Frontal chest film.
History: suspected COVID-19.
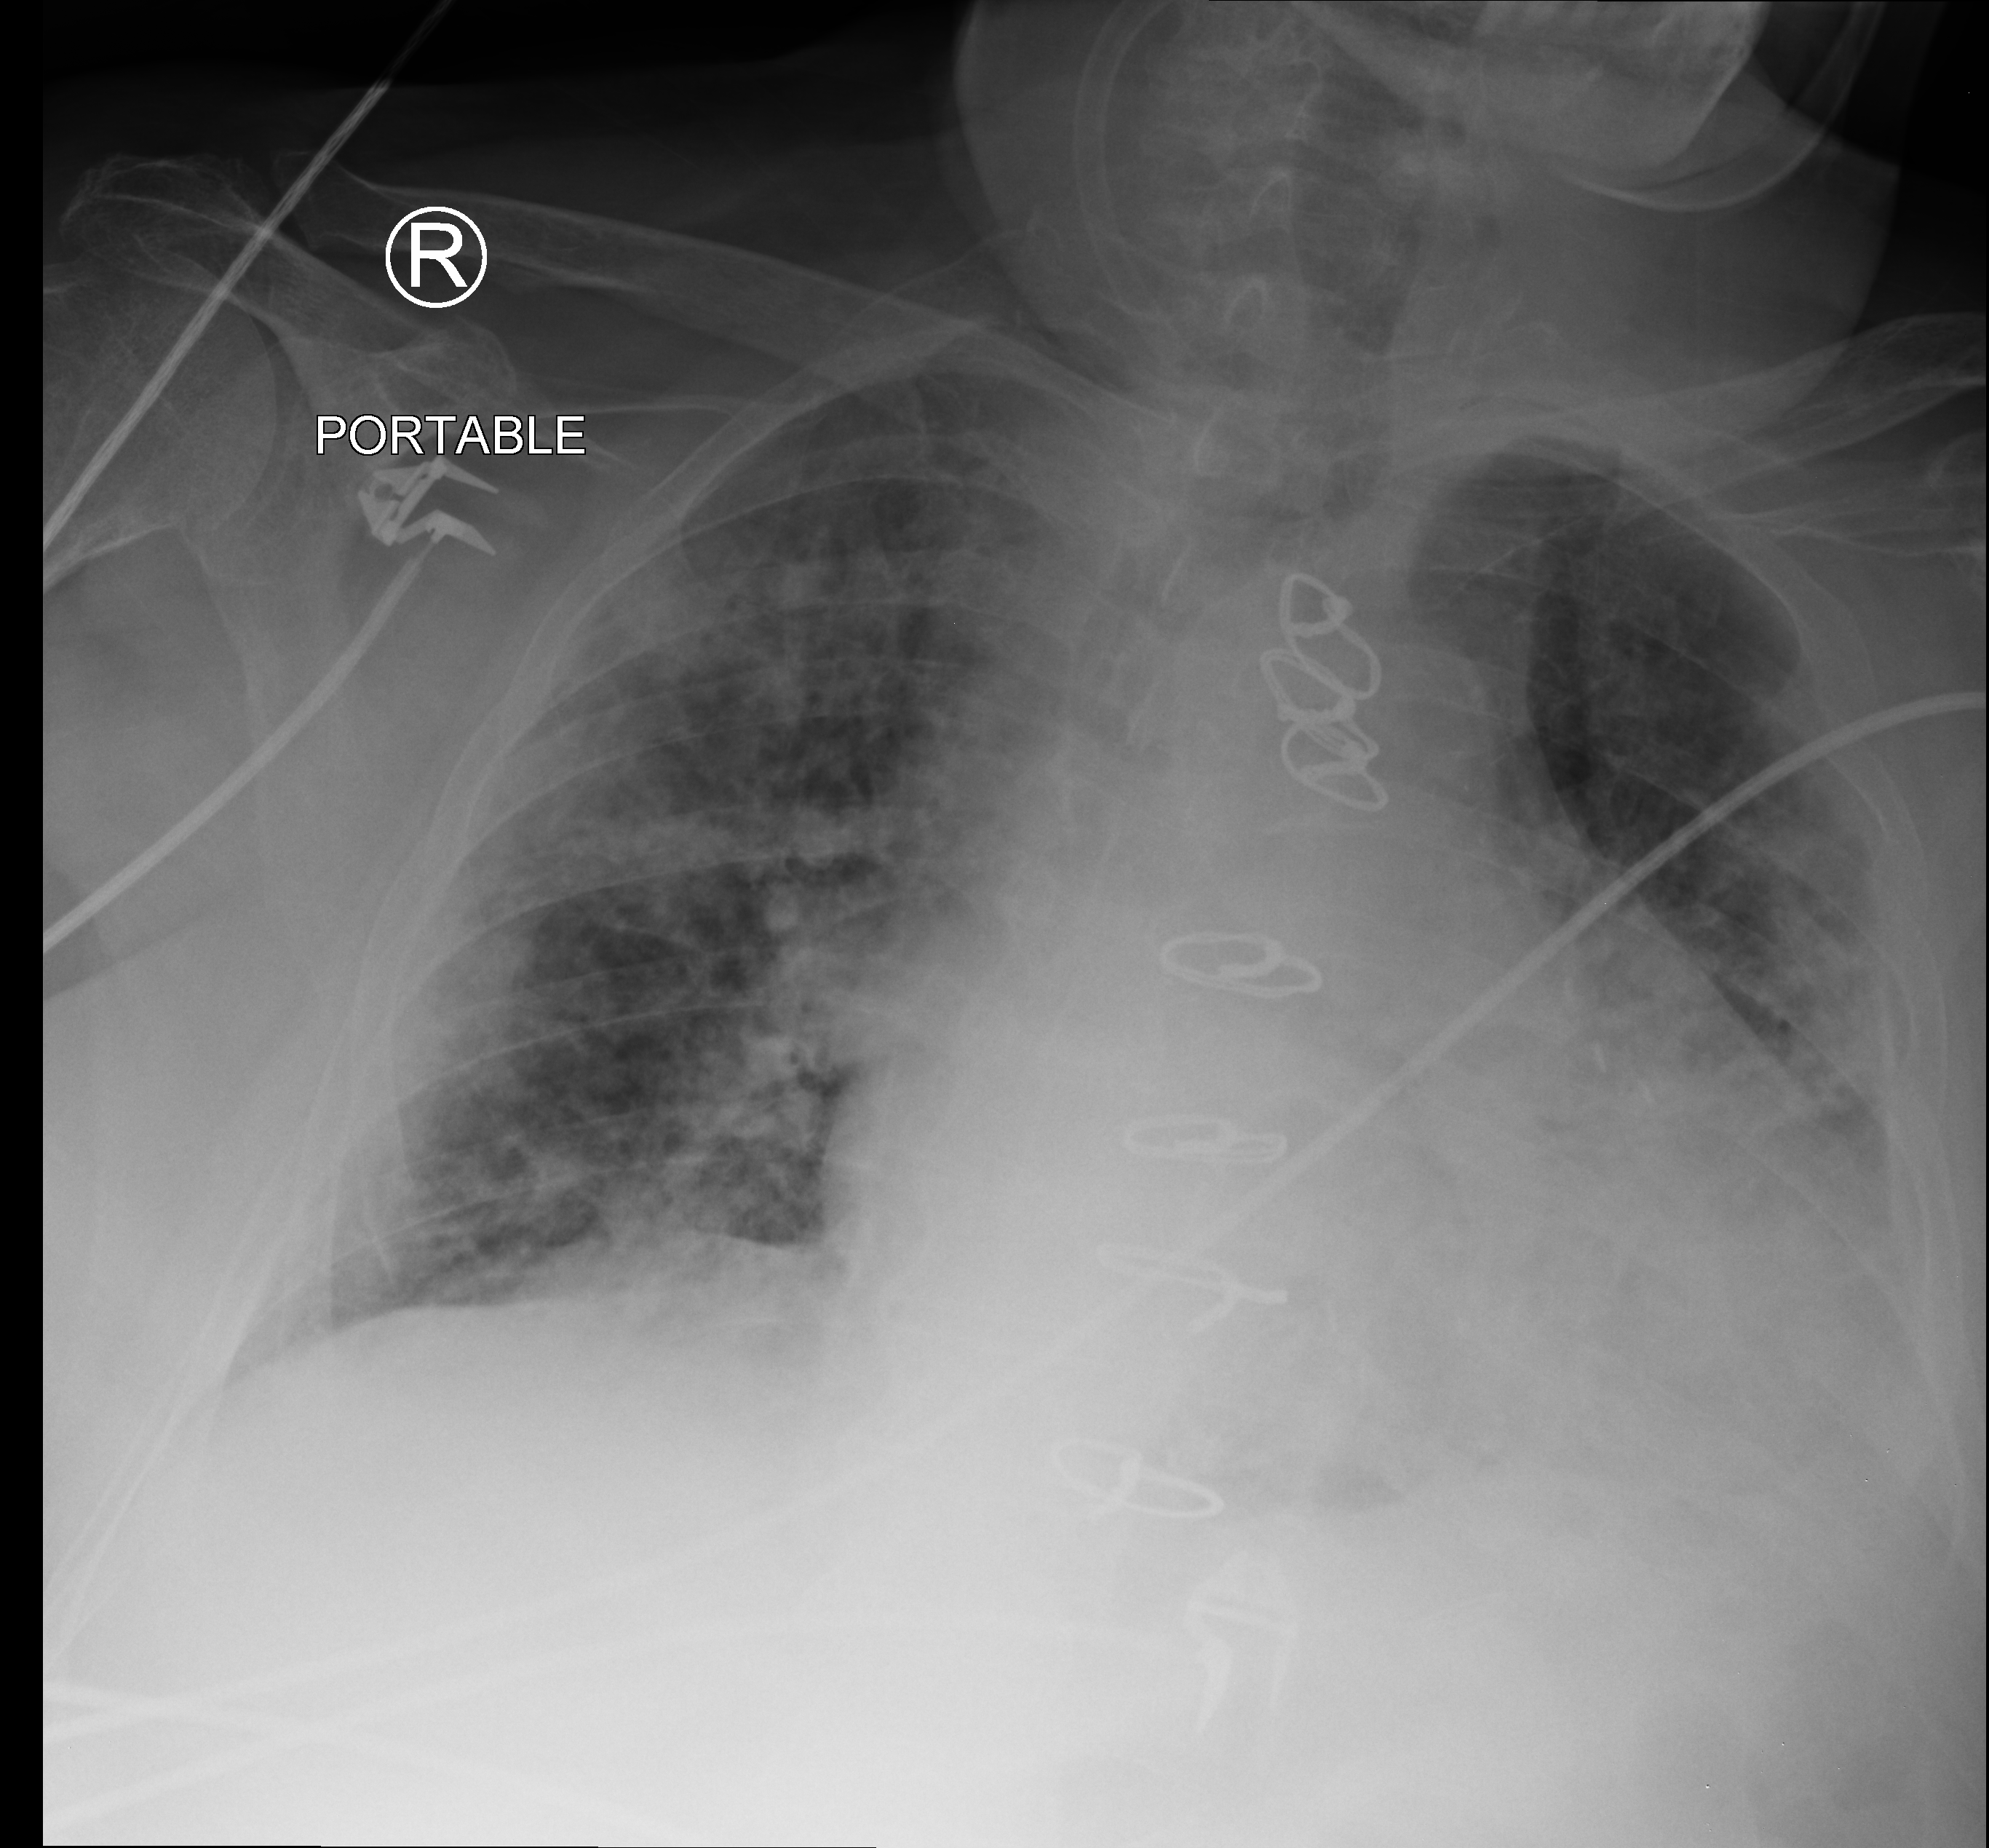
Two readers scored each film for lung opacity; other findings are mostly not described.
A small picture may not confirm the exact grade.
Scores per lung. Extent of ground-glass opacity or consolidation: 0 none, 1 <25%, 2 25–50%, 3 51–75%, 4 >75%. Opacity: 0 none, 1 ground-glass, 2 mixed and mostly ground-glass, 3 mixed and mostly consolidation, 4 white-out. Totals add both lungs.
Reader 1: extent right 3, left 2 (total 5); opacity right 2, left 2 (total 4).
Reader 2: extent right 3, left 2 (total 5); opacity right 2, left 2 (total 4).